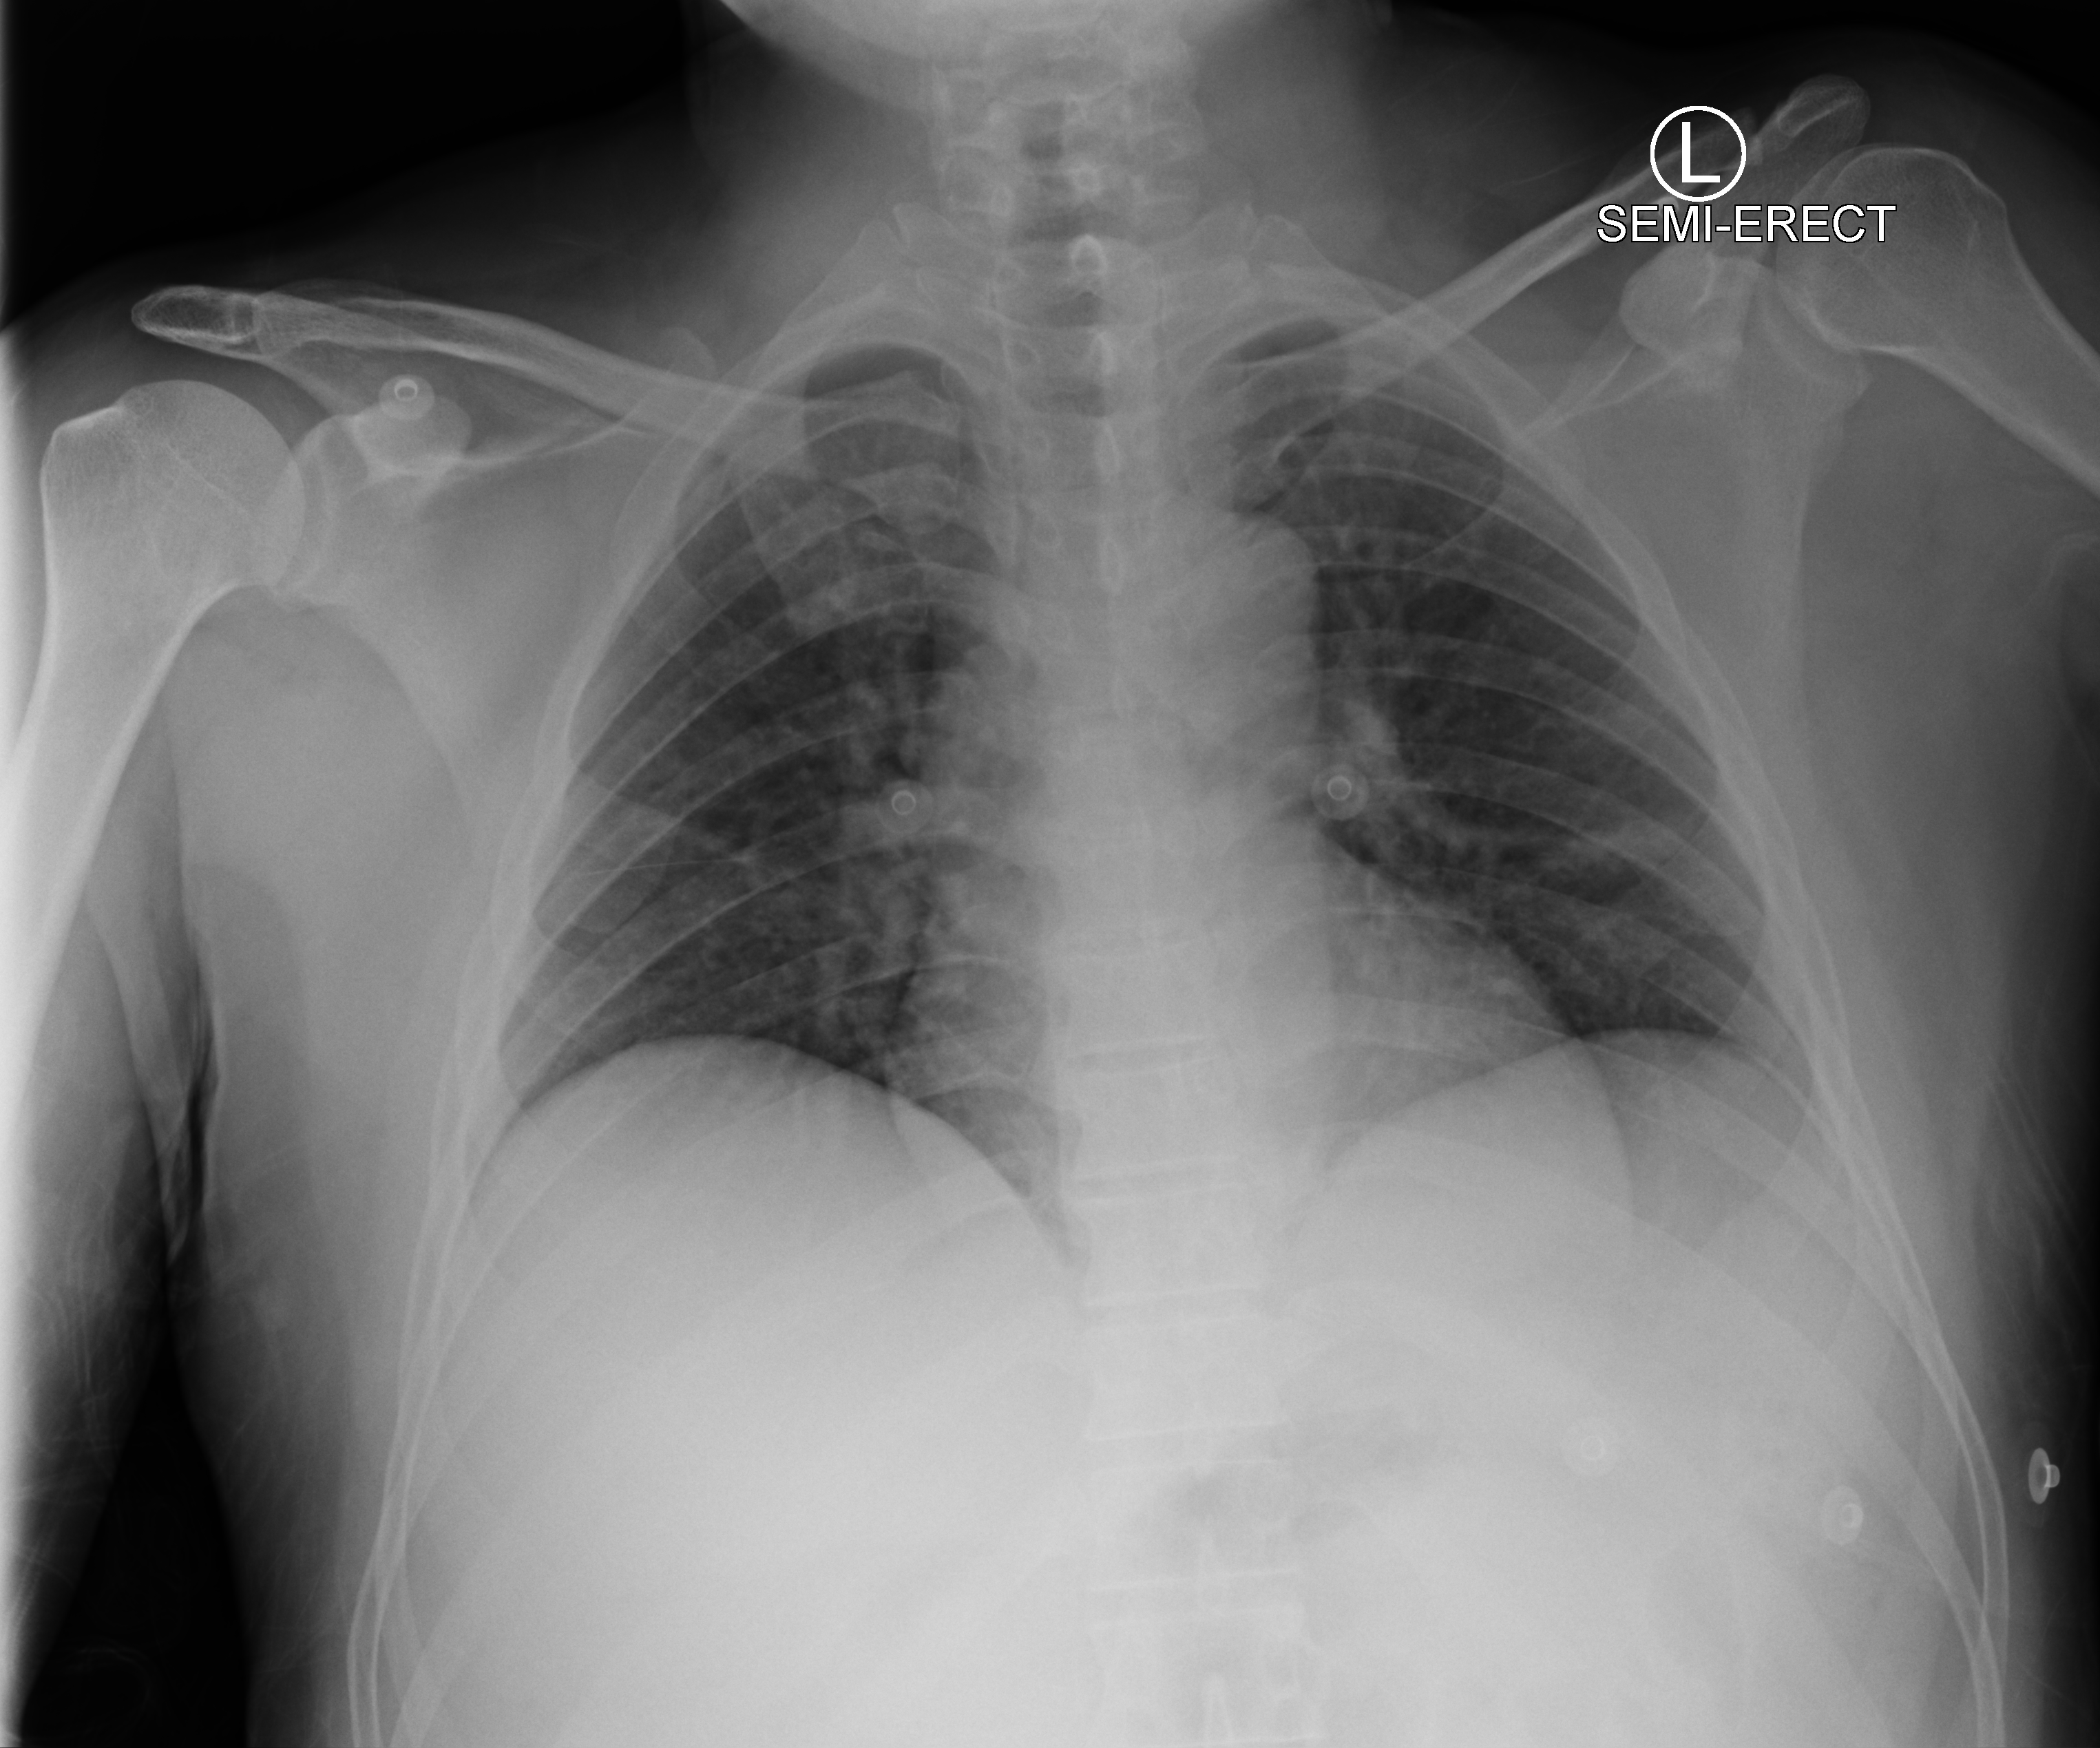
Chest X-ray, frontal view.
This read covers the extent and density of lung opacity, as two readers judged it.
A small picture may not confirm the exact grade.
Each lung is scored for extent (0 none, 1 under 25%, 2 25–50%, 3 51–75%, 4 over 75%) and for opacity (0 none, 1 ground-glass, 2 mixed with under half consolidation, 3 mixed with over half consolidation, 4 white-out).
{"reads": [{"right_extent": 0, "right_opacity": 0, "left_extent": 1, "left_opacity": 1}, {"right_extent": 0, "right_opacity": 0, "left_extent": 1, "left_opacity": 1}]}